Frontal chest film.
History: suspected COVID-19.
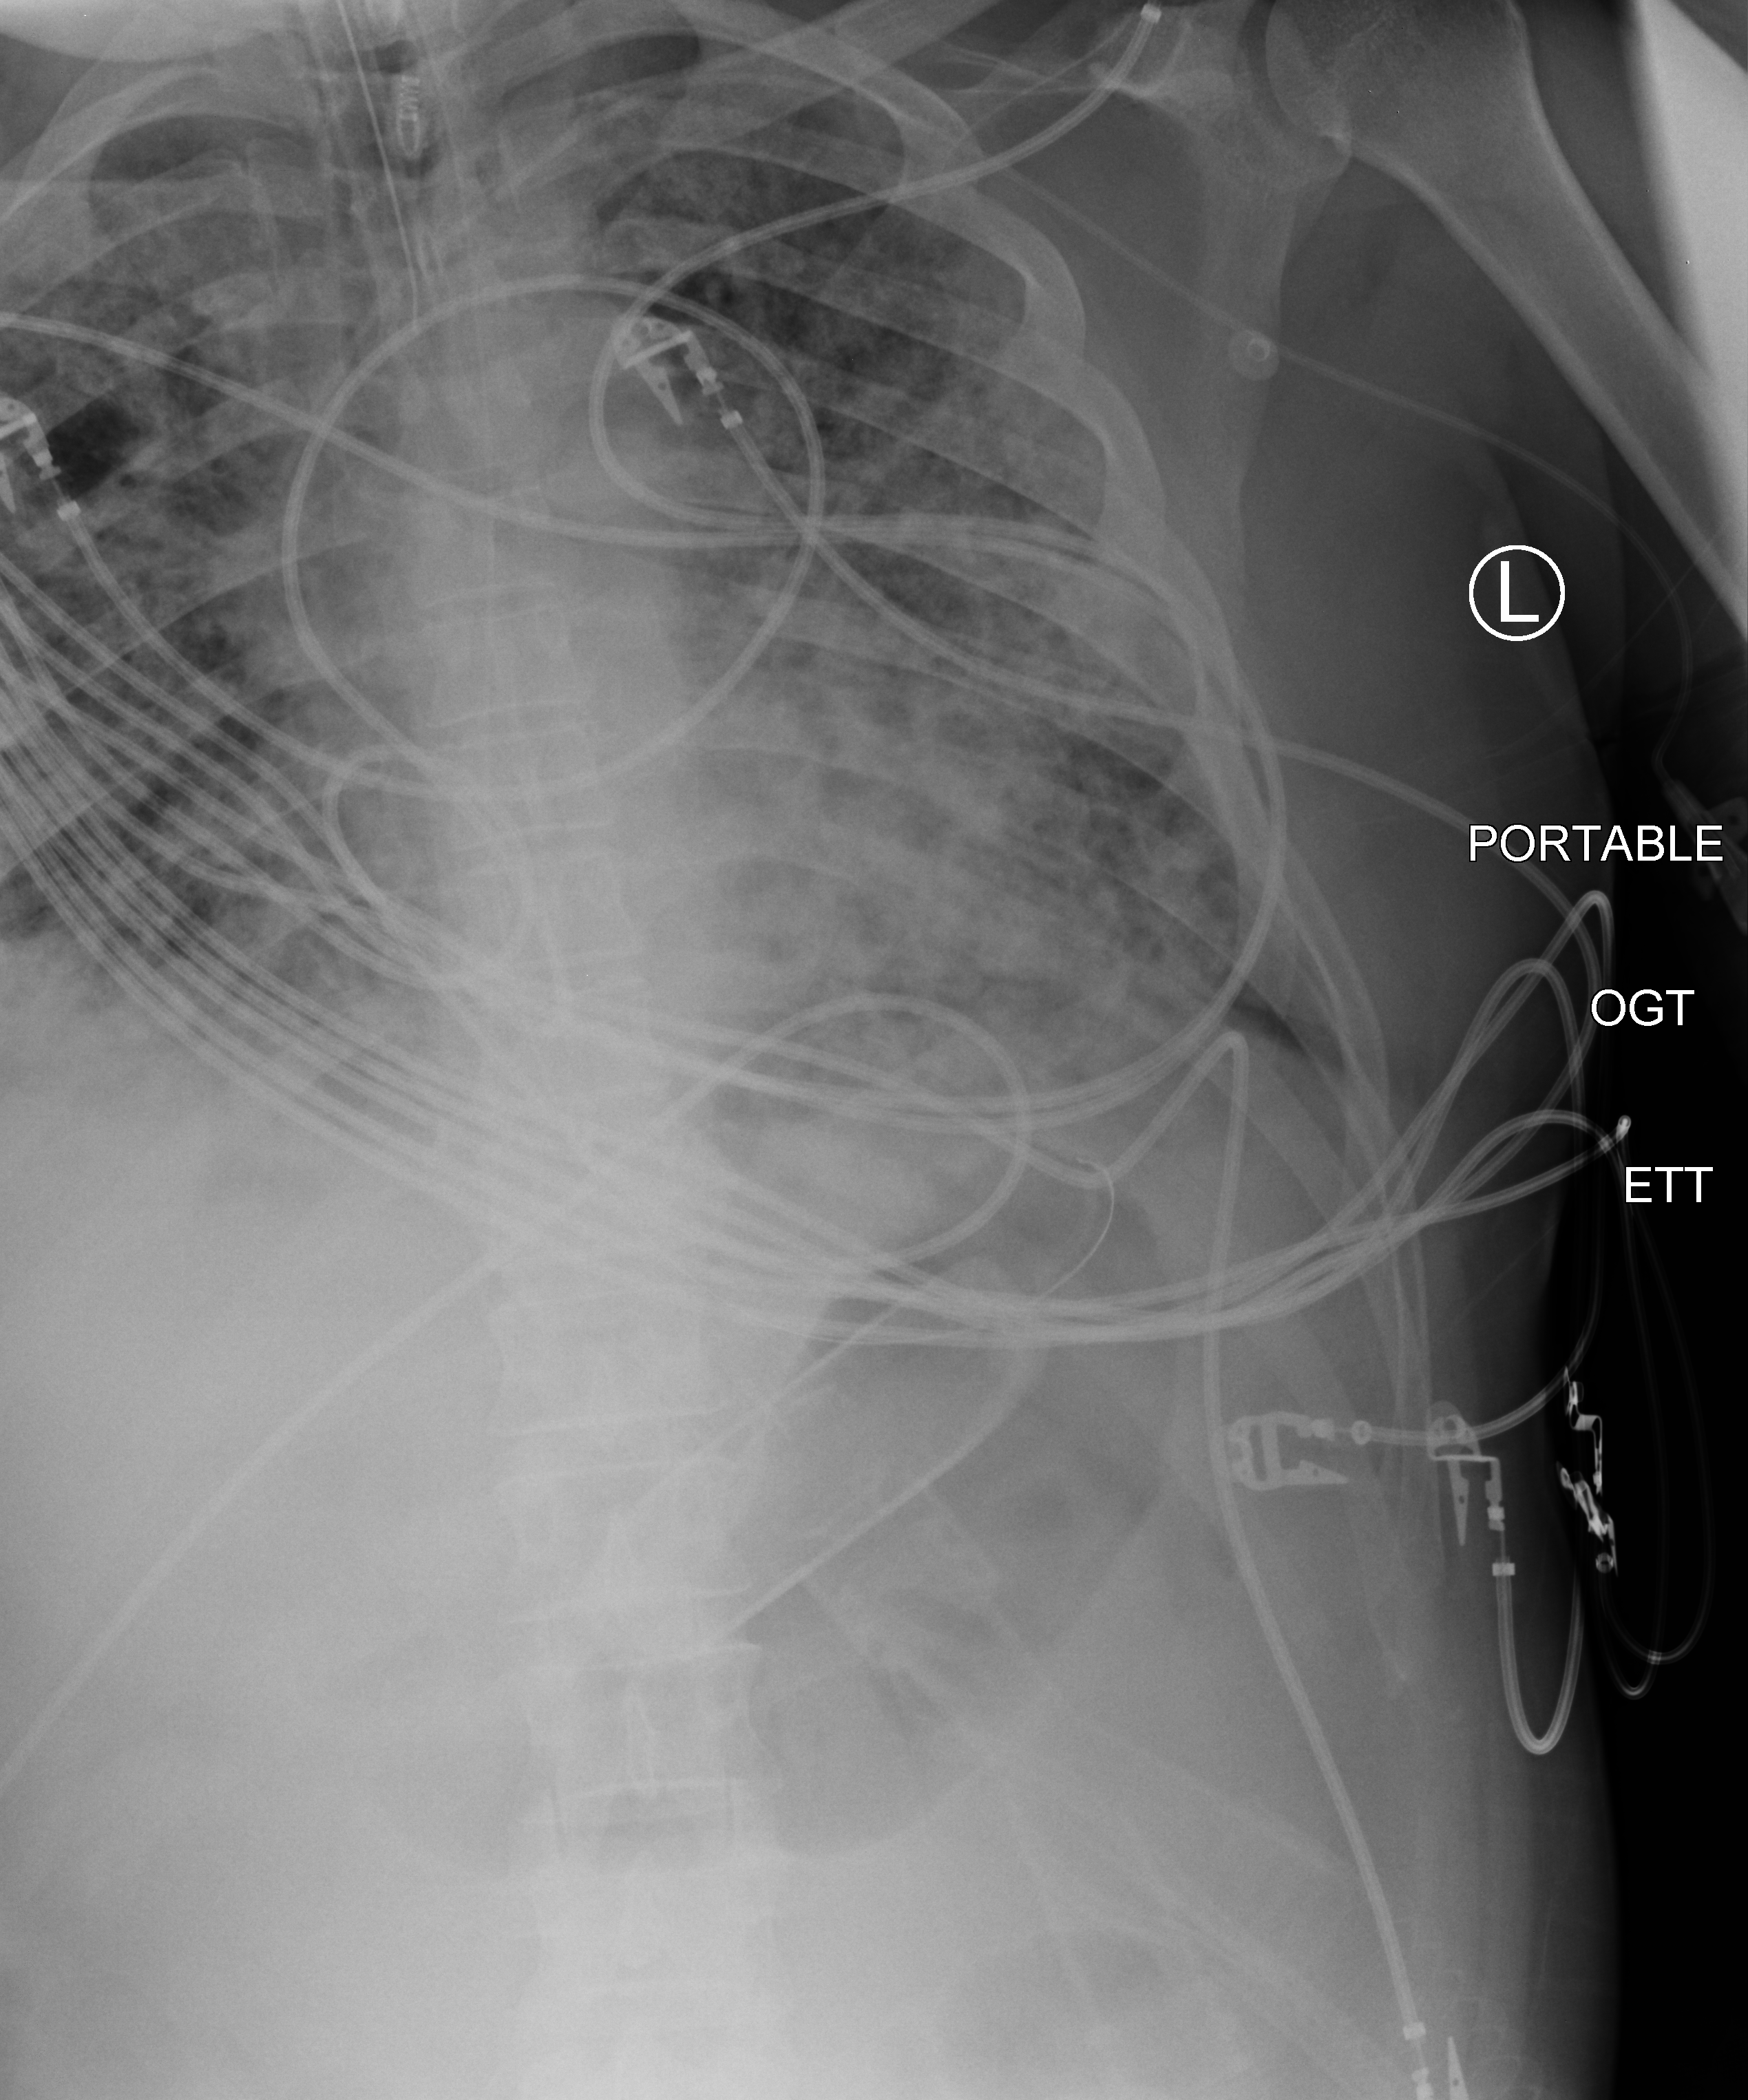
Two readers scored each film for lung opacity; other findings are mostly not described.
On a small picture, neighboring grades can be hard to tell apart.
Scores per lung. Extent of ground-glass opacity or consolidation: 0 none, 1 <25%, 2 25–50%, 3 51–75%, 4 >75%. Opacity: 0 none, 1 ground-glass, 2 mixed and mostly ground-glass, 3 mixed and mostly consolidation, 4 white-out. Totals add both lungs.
Reader 1: extent right 4, left 4 (total 8); opacity right 3, left 3 (total 6).
Reader 2: extent right 4, left 4 (total 8); opacity right 3, left 3 (total 6).
Note: nasogastric tube present.